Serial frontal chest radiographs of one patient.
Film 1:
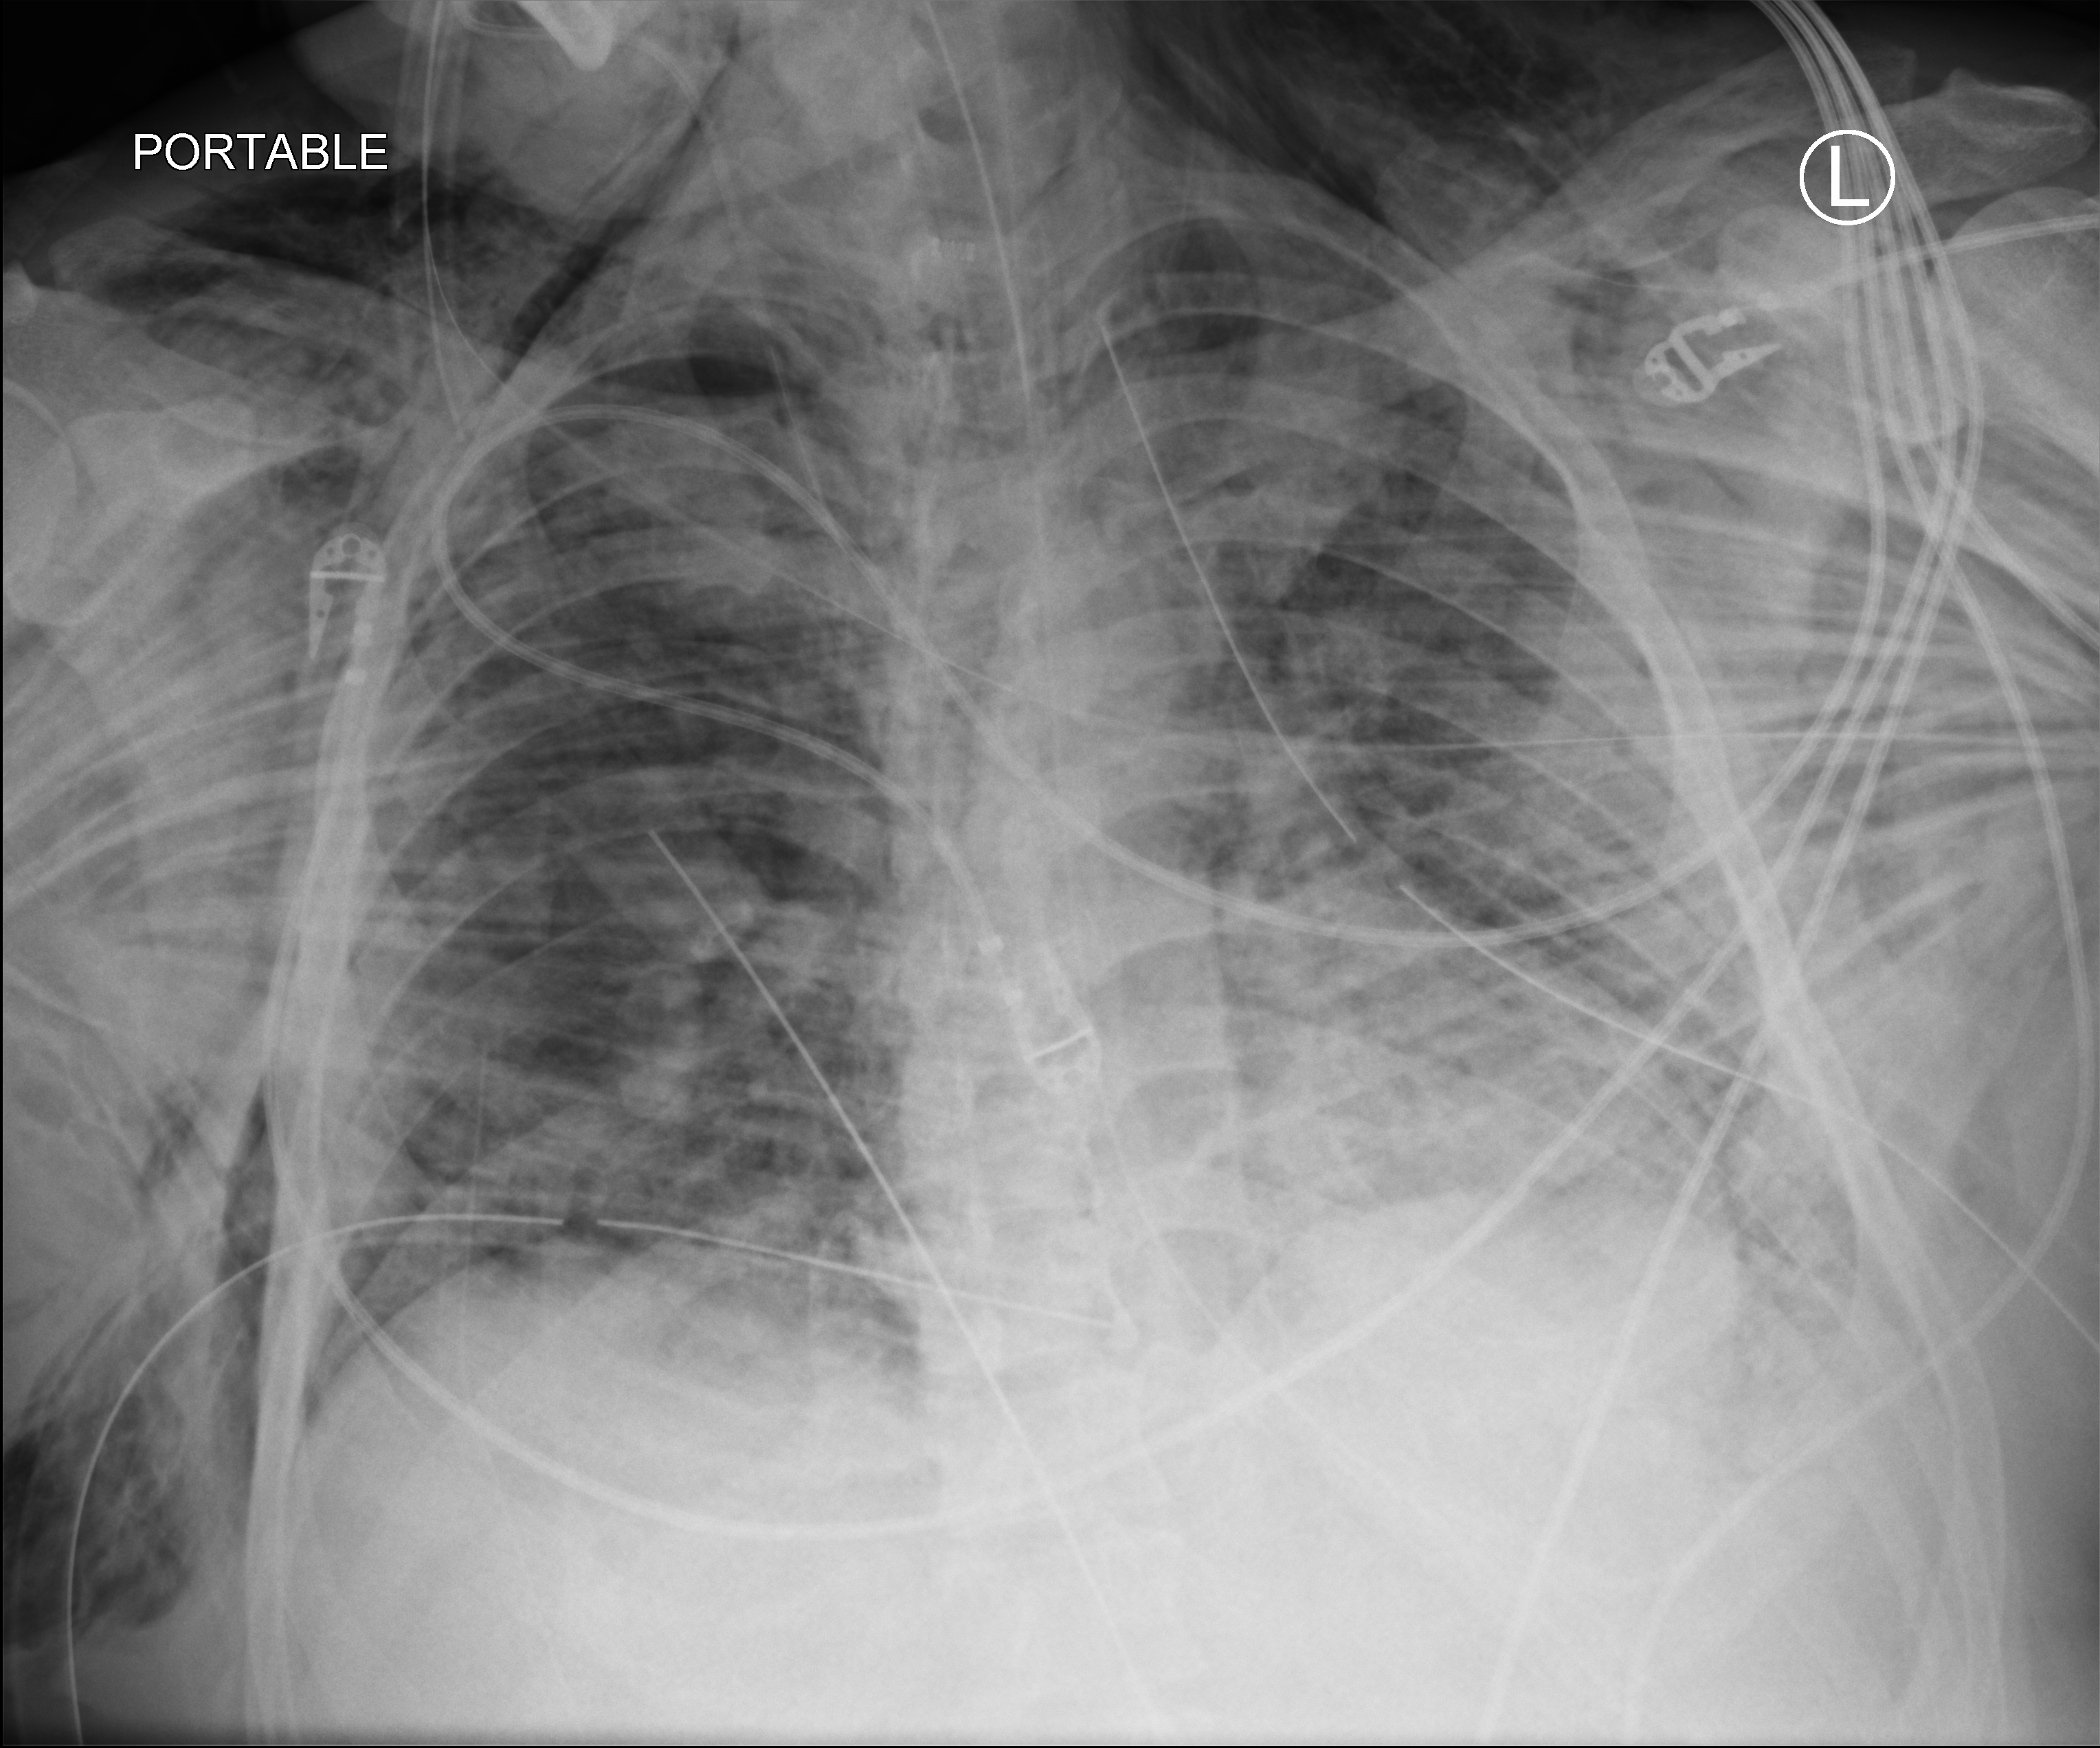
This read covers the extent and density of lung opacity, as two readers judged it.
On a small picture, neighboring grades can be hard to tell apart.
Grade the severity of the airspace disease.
Right lung: one reader saw mixed opacity, mostly consolidation, involving 51–75%; the other saw mixed opacity, mostly ground-glass, involving over 75%. Left lung: one reader saw mixed opacity, mostly consolidation, involving 51–75%; the other saw mixed opacity, mostly ground-glass, involving over 75%.
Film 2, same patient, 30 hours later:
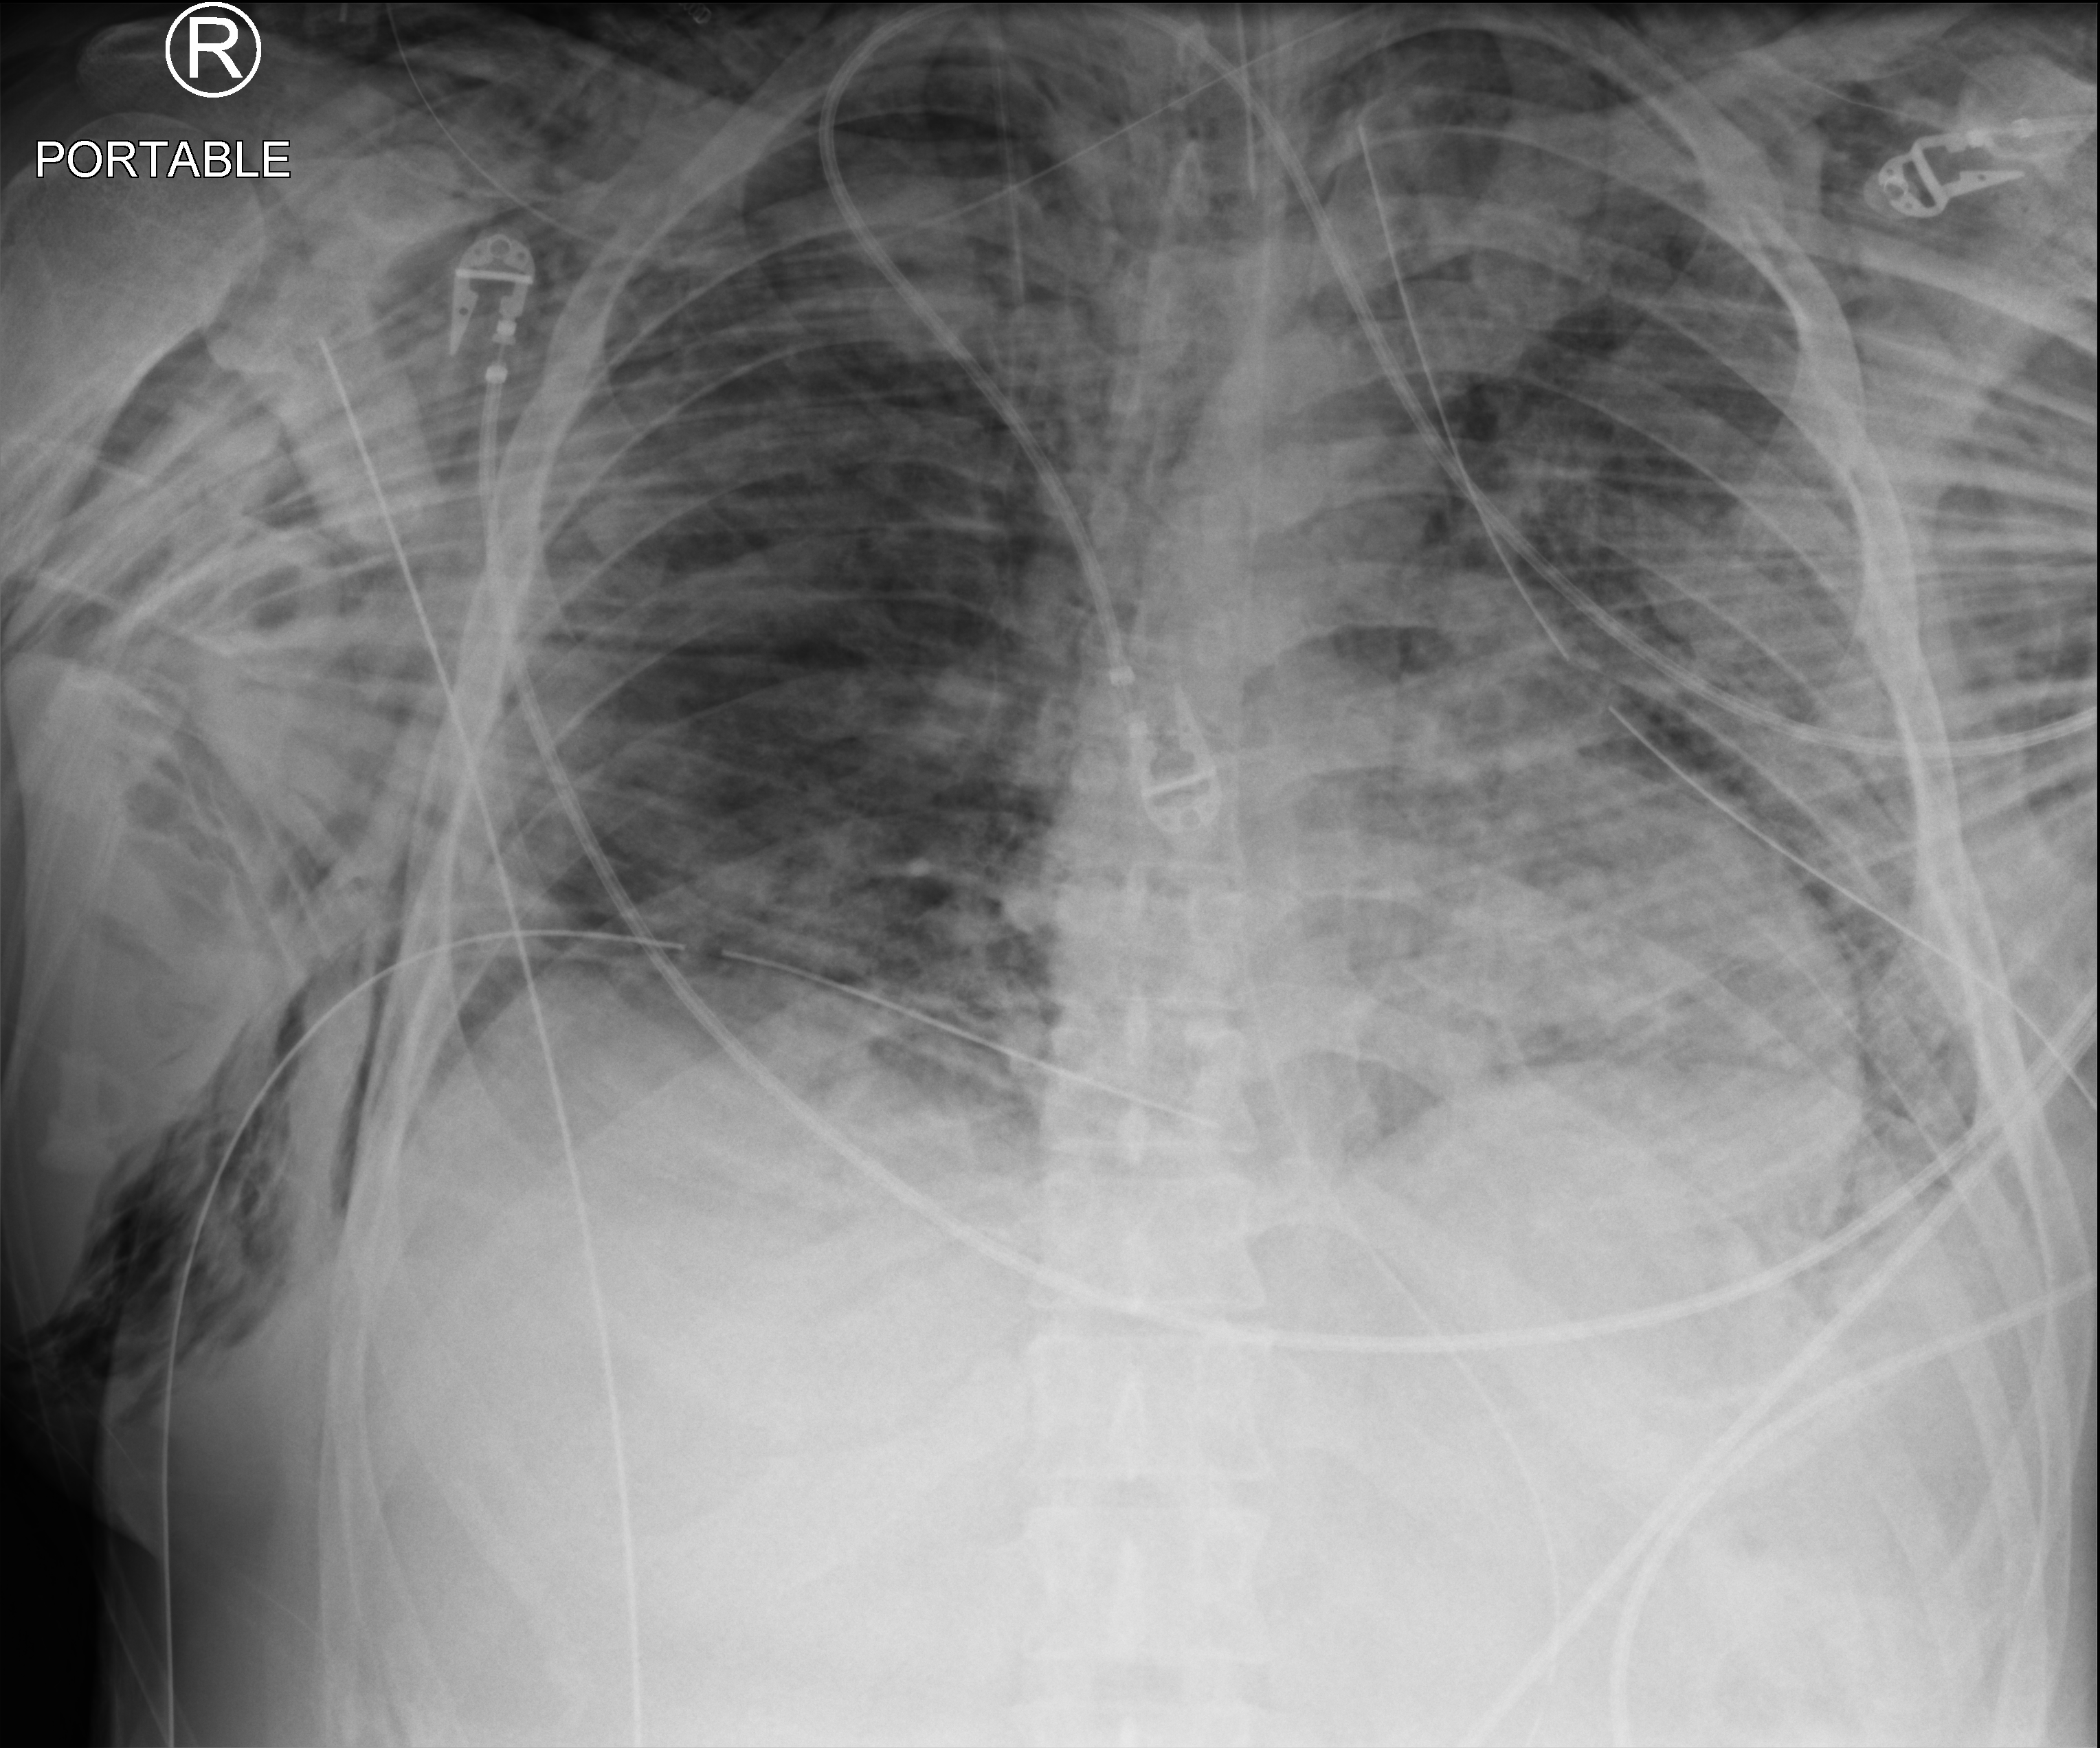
Right lung: one reader saw mixed opacity, mostly consolidation, involving 51–75%; the other saw mixed opacity, mostly ground-glass, involving over 75%. Left lung: one reader saw mixed opacity, mostly consolidation, involving 51–75%; the other saw mixed opacity, mostly ground-glass, involving over 75%.
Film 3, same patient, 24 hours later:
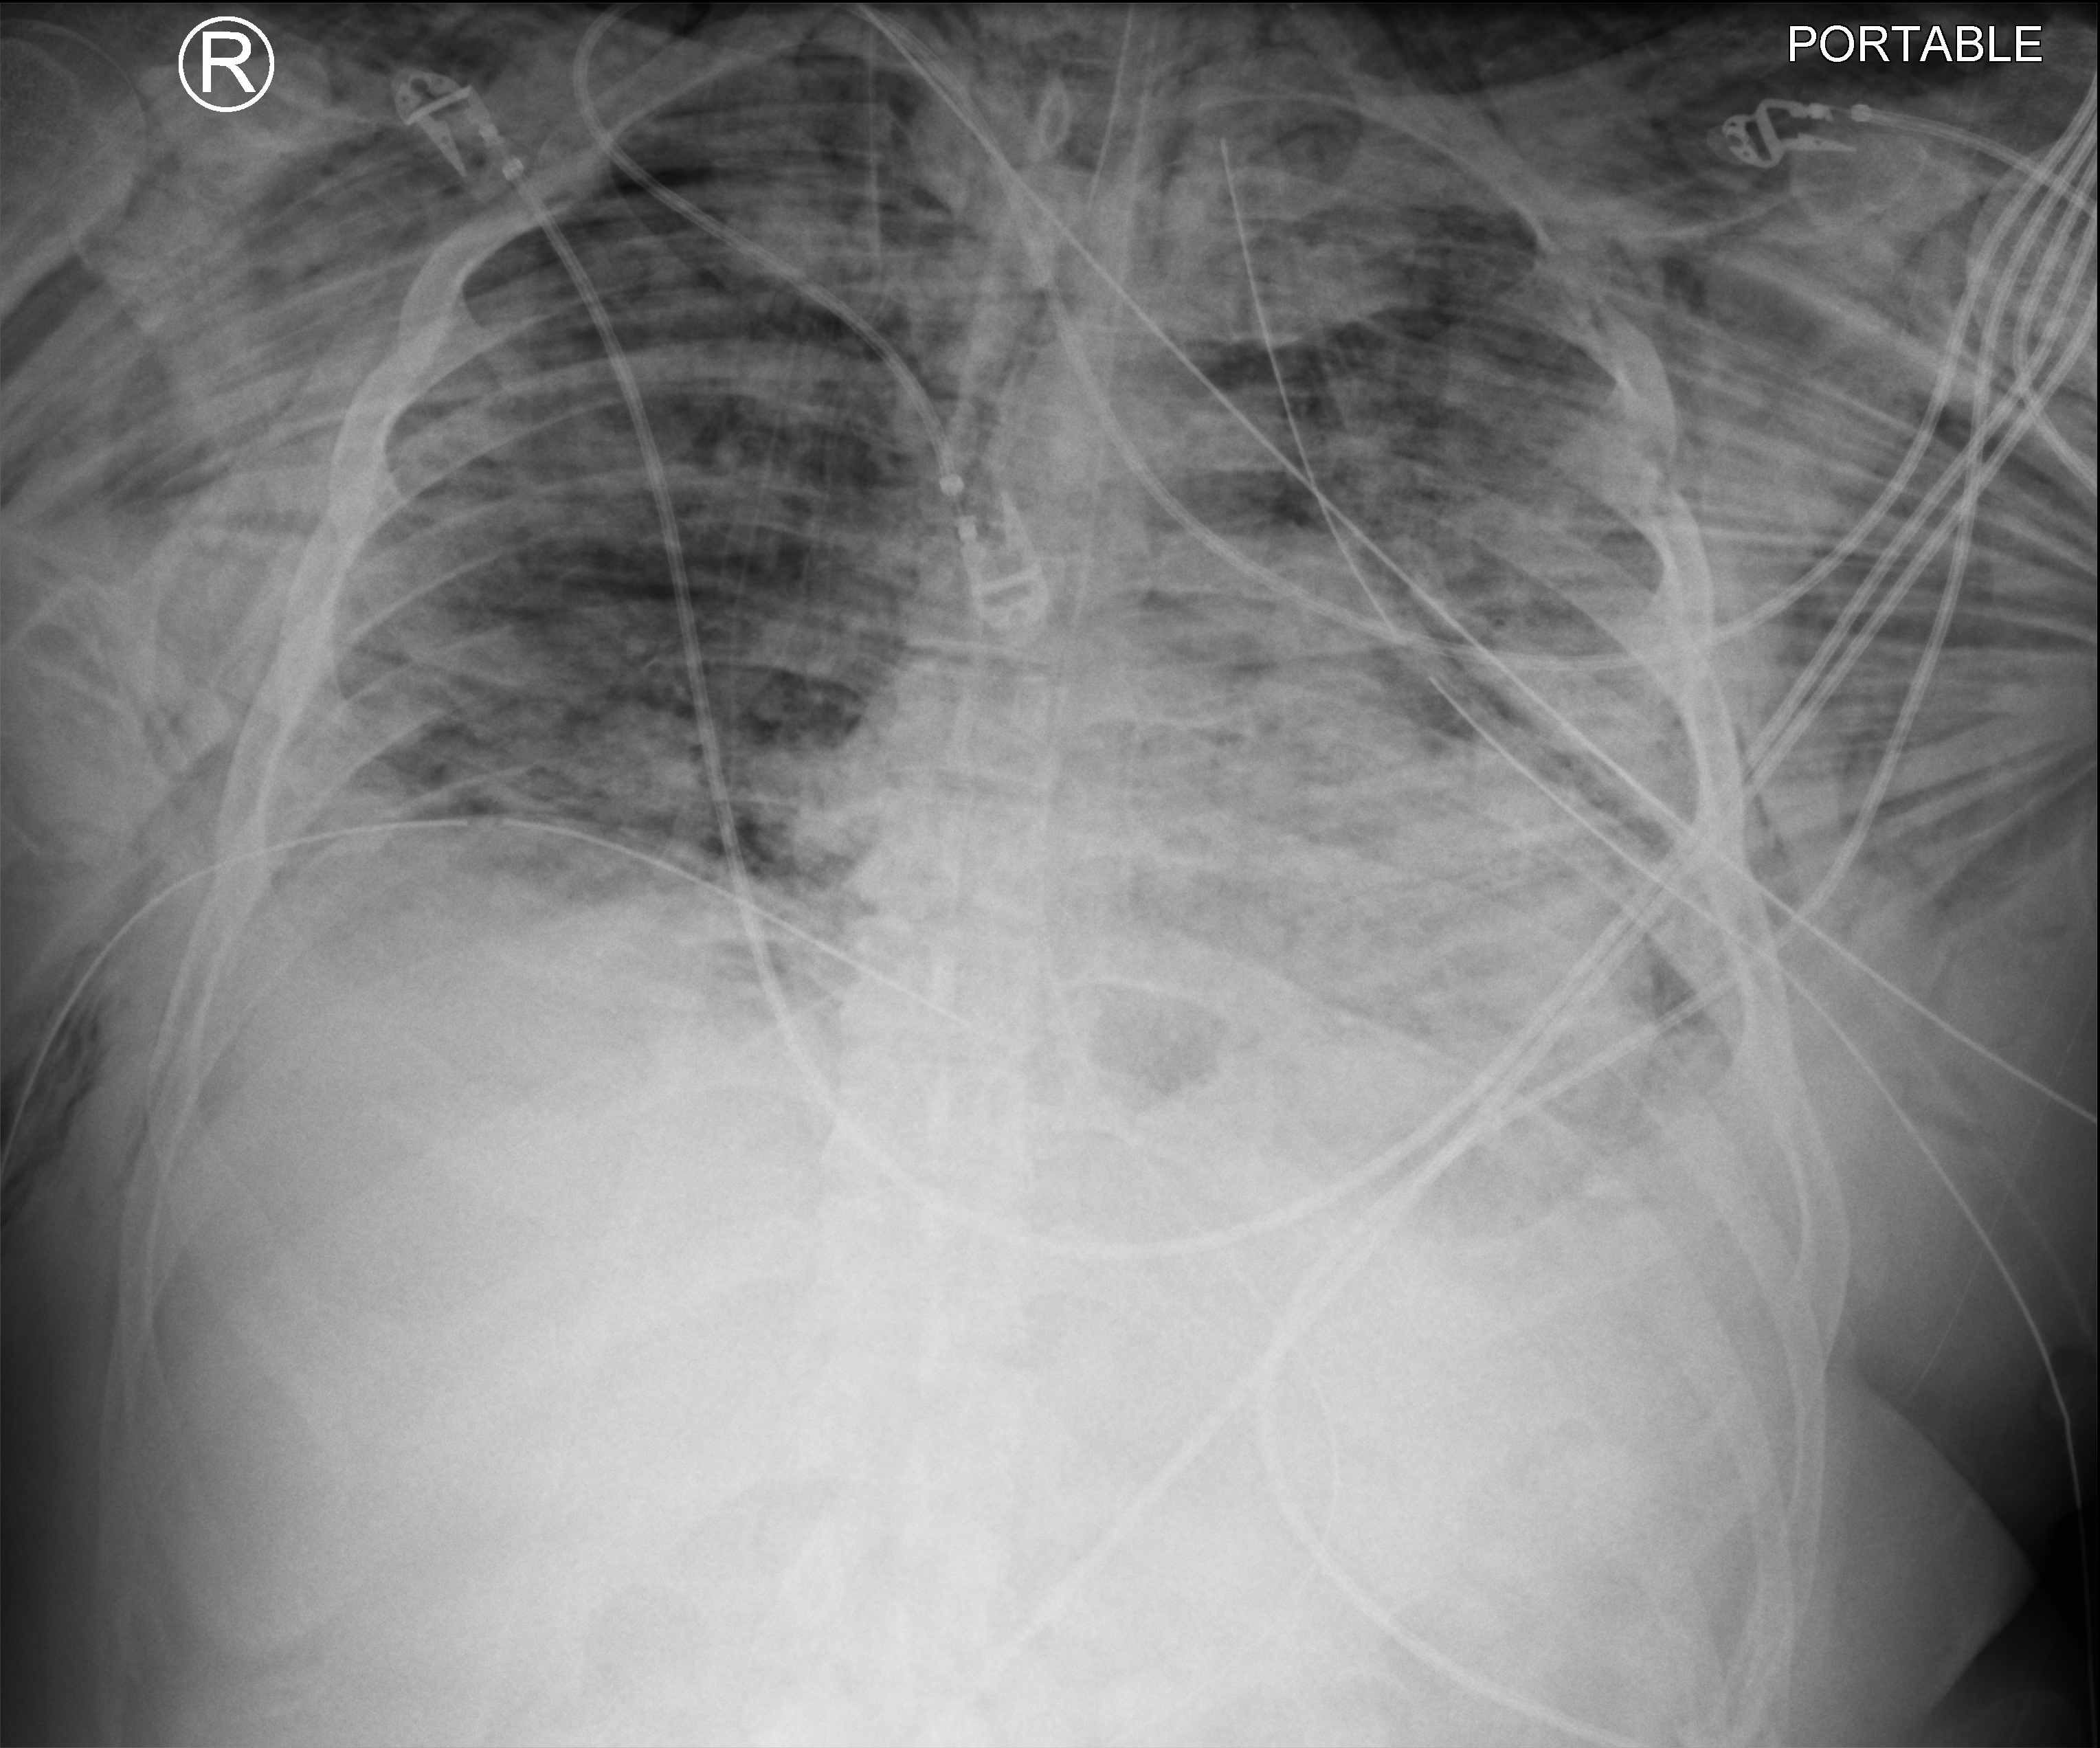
Right lung: one reader saw mixed opacity, mostly consolidation, involving 51–75%; the other saw mixed opacity, mostly ground-glass, involving over 75%. Left lung: one reader saw mixed opacity, mostly consolidation, involving 51–75%; the other saw mixed opacity, mostly ground-glass, involving over 75%.
Mean total extent is 7 of 8 on both the first and the last film.